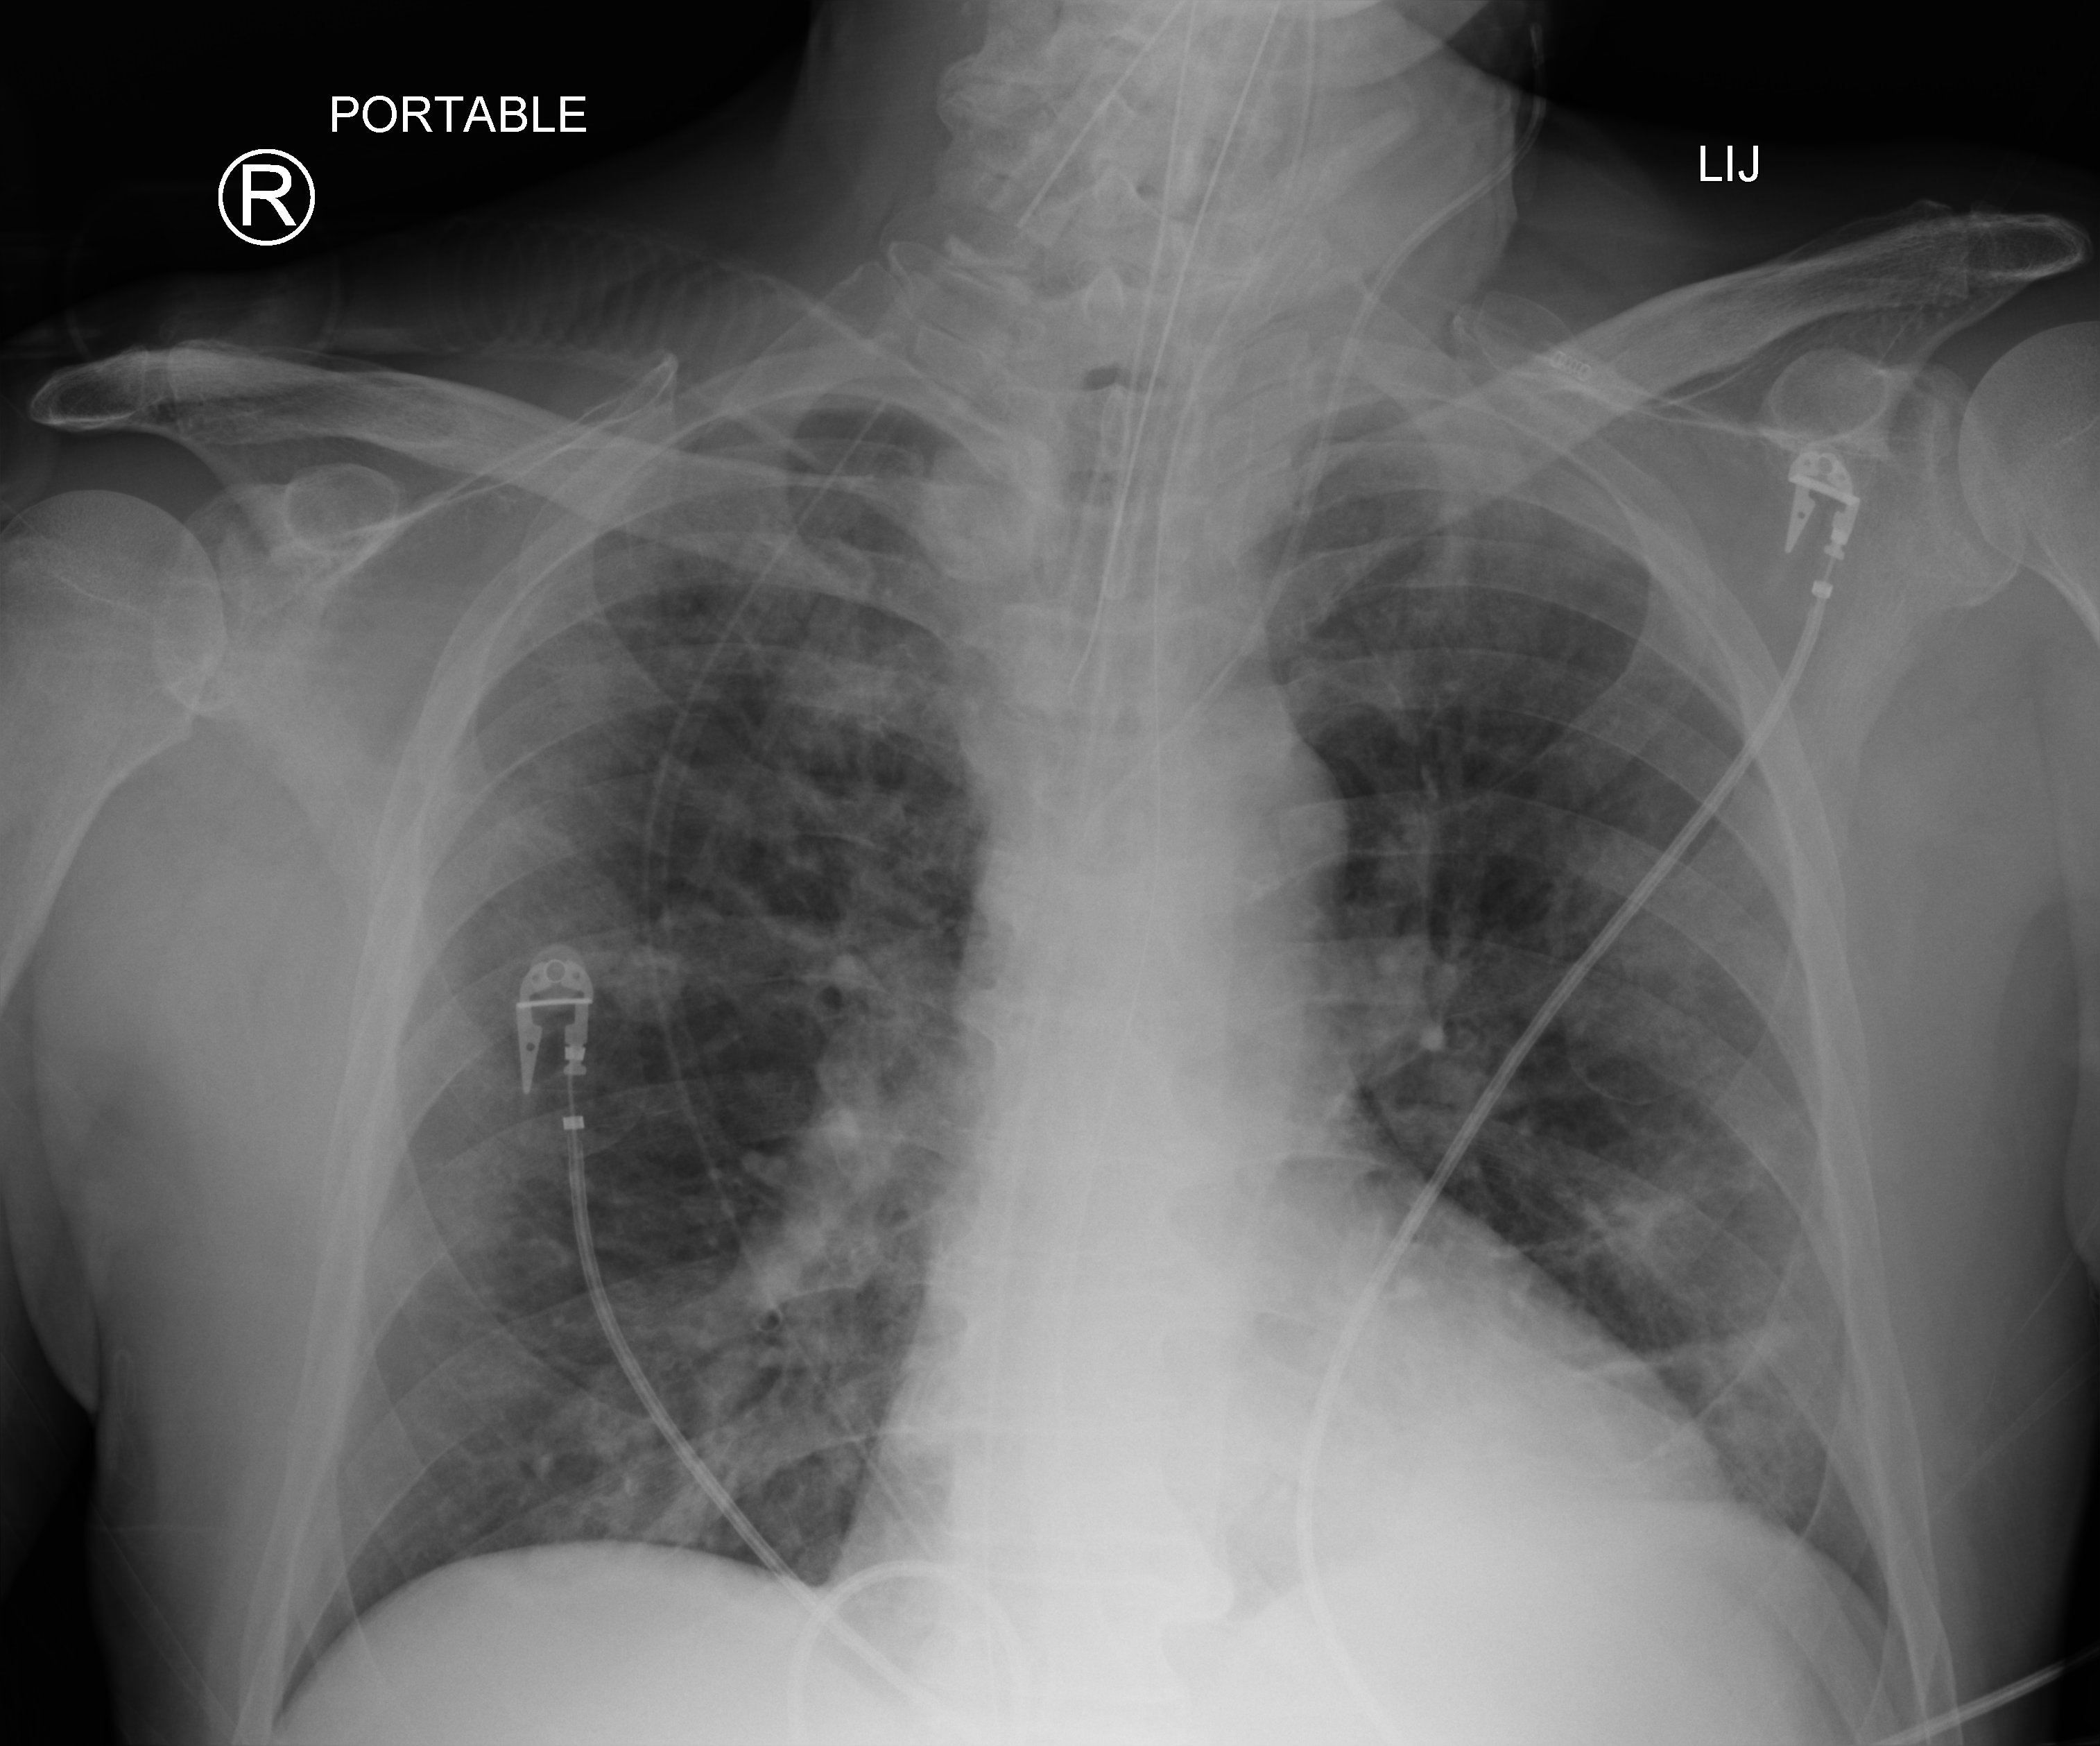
Chest X-ray, frontal view.
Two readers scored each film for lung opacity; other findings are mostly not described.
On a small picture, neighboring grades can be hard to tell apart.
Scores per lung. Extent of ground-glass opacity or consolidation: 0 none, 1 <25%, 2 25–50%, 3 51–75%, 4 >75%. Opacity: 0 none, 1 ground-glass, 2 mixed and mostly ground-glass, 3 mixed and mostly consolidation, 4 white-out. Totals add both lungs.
{"reads": [{"right_extent": 4, "right_opacity": 2, "left_extent": 3, "left_opacity": 2}, {"right_extent": 4, "right_opacity": 2, "left_extent": 4, "left_opacity": 2}]}